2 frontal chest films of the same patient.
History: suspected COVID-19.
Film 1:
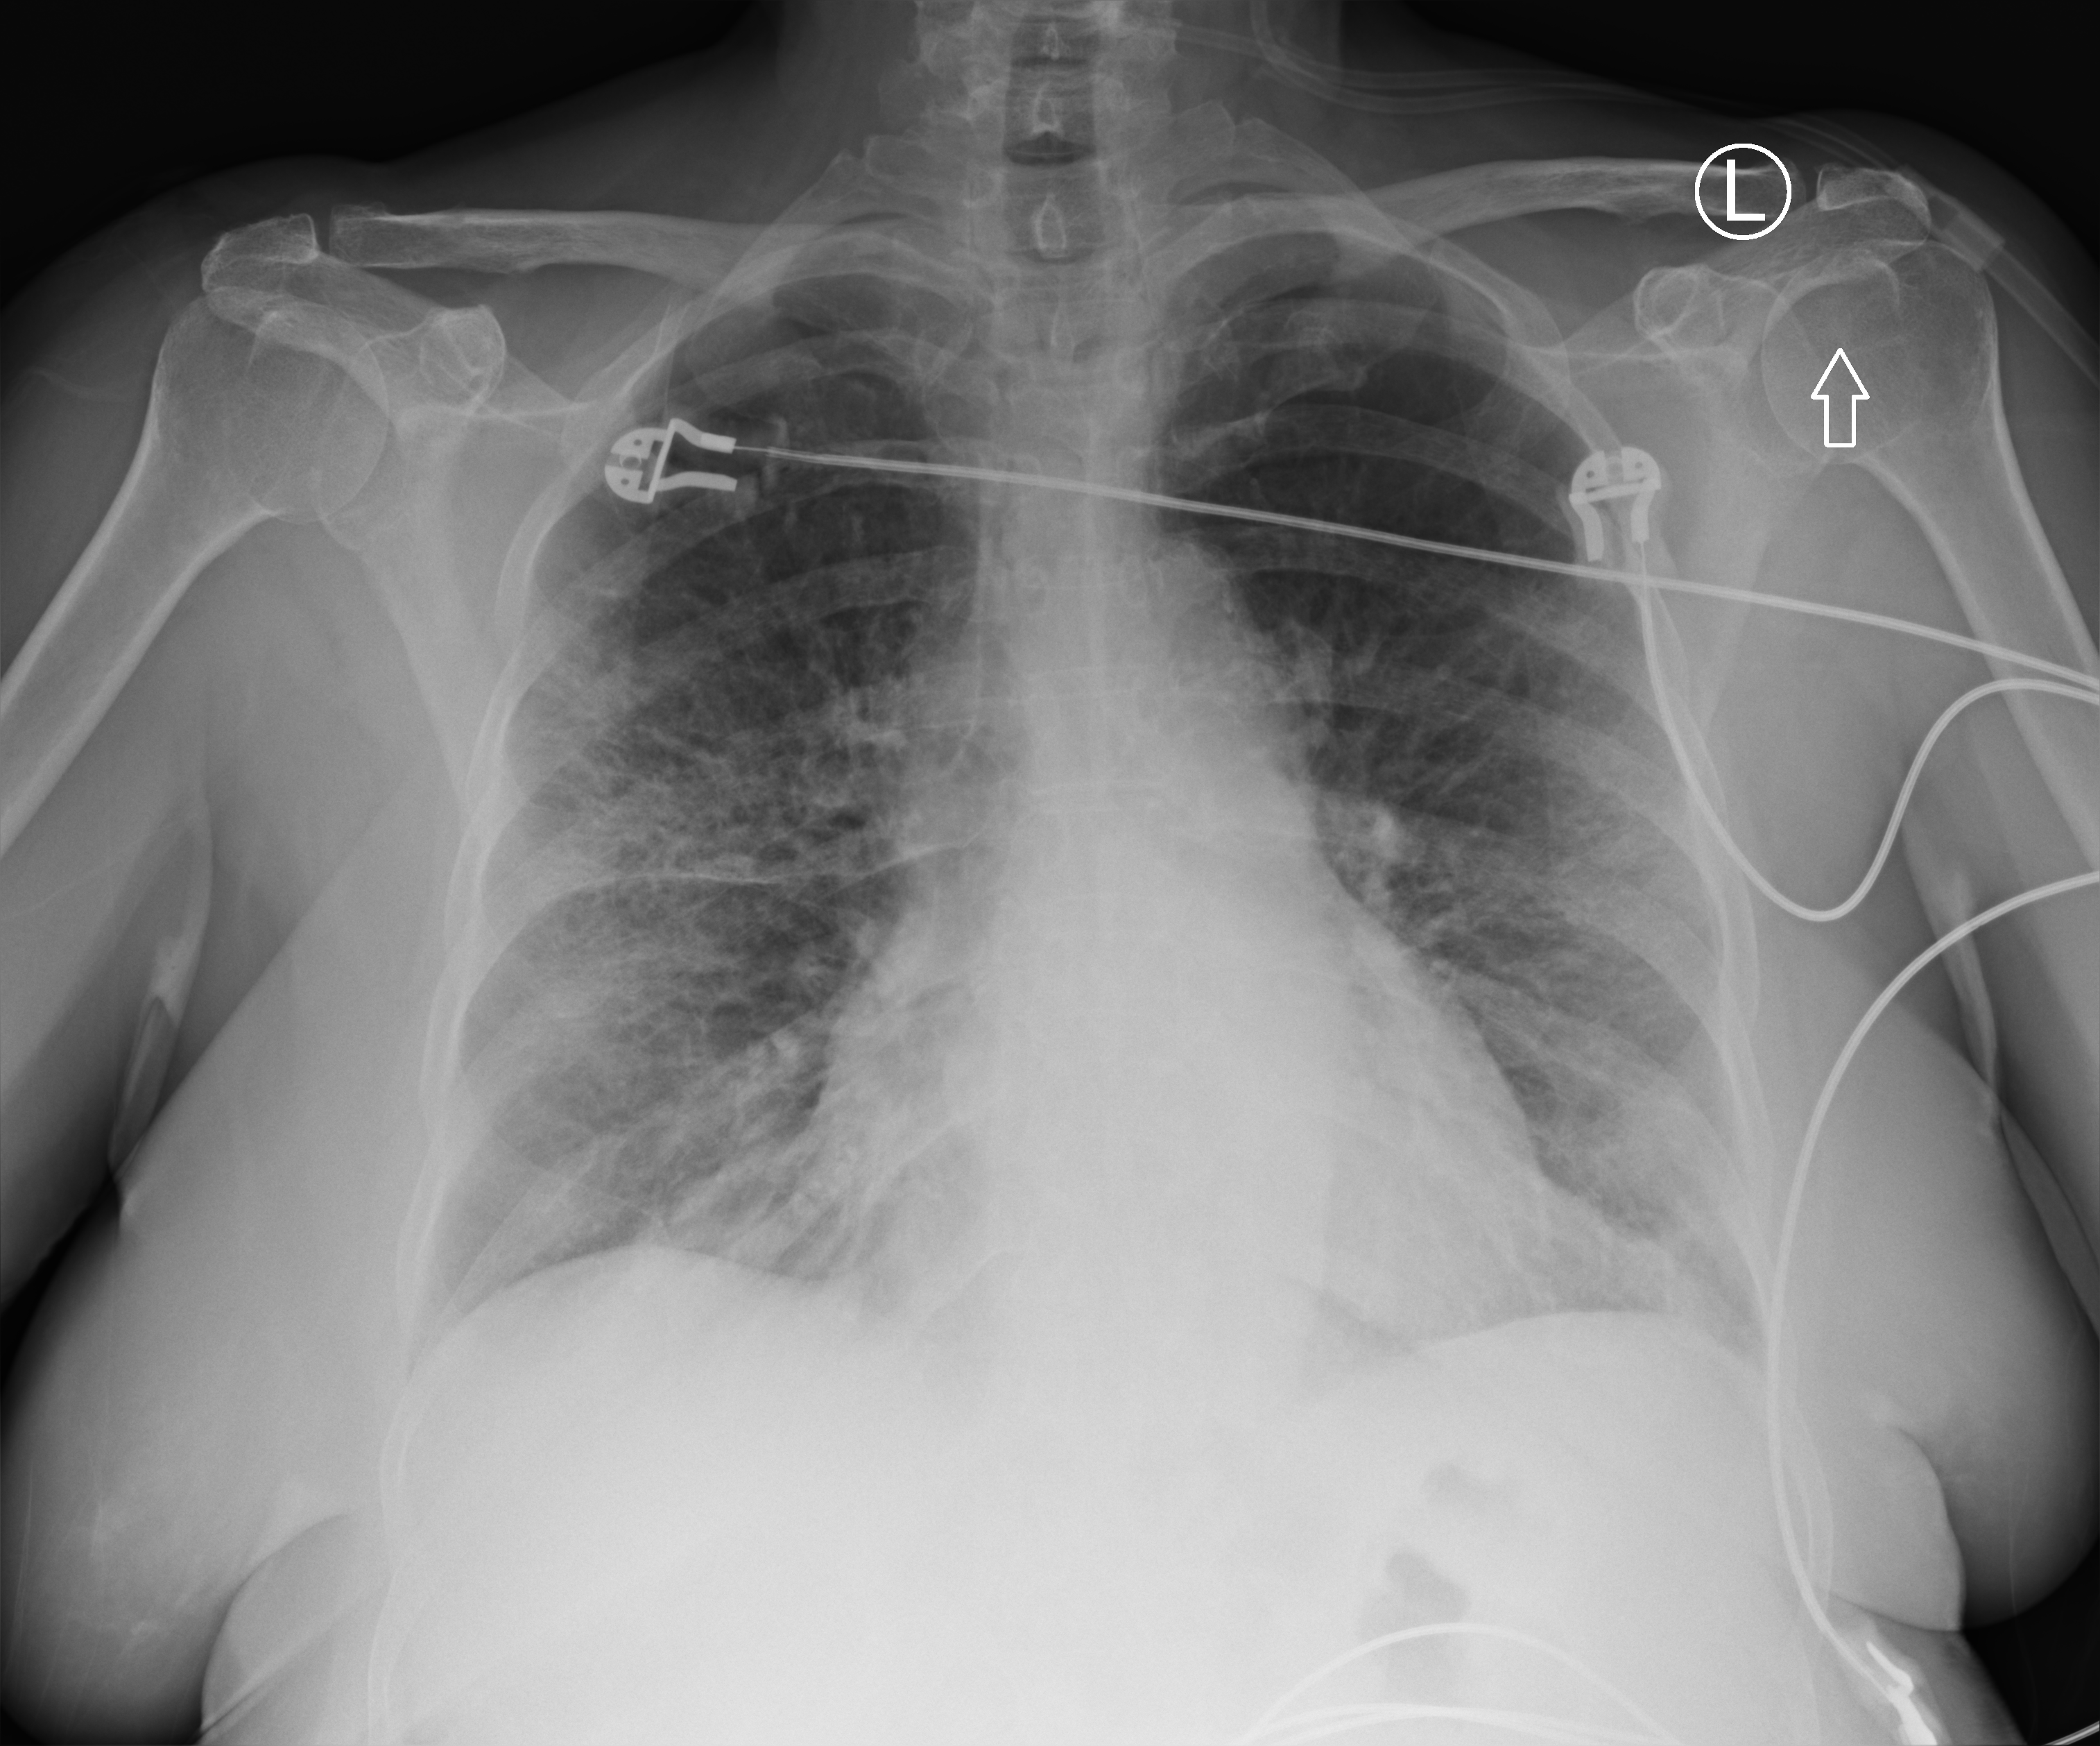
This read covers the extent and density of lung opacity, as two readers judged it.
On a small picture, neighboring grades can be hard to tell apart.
Right lung: mixed opacity, mostly ground-glass, involving 25–75% (readers differ). Left lung: ground-glass opacity, involving up to 50% (readers differ).
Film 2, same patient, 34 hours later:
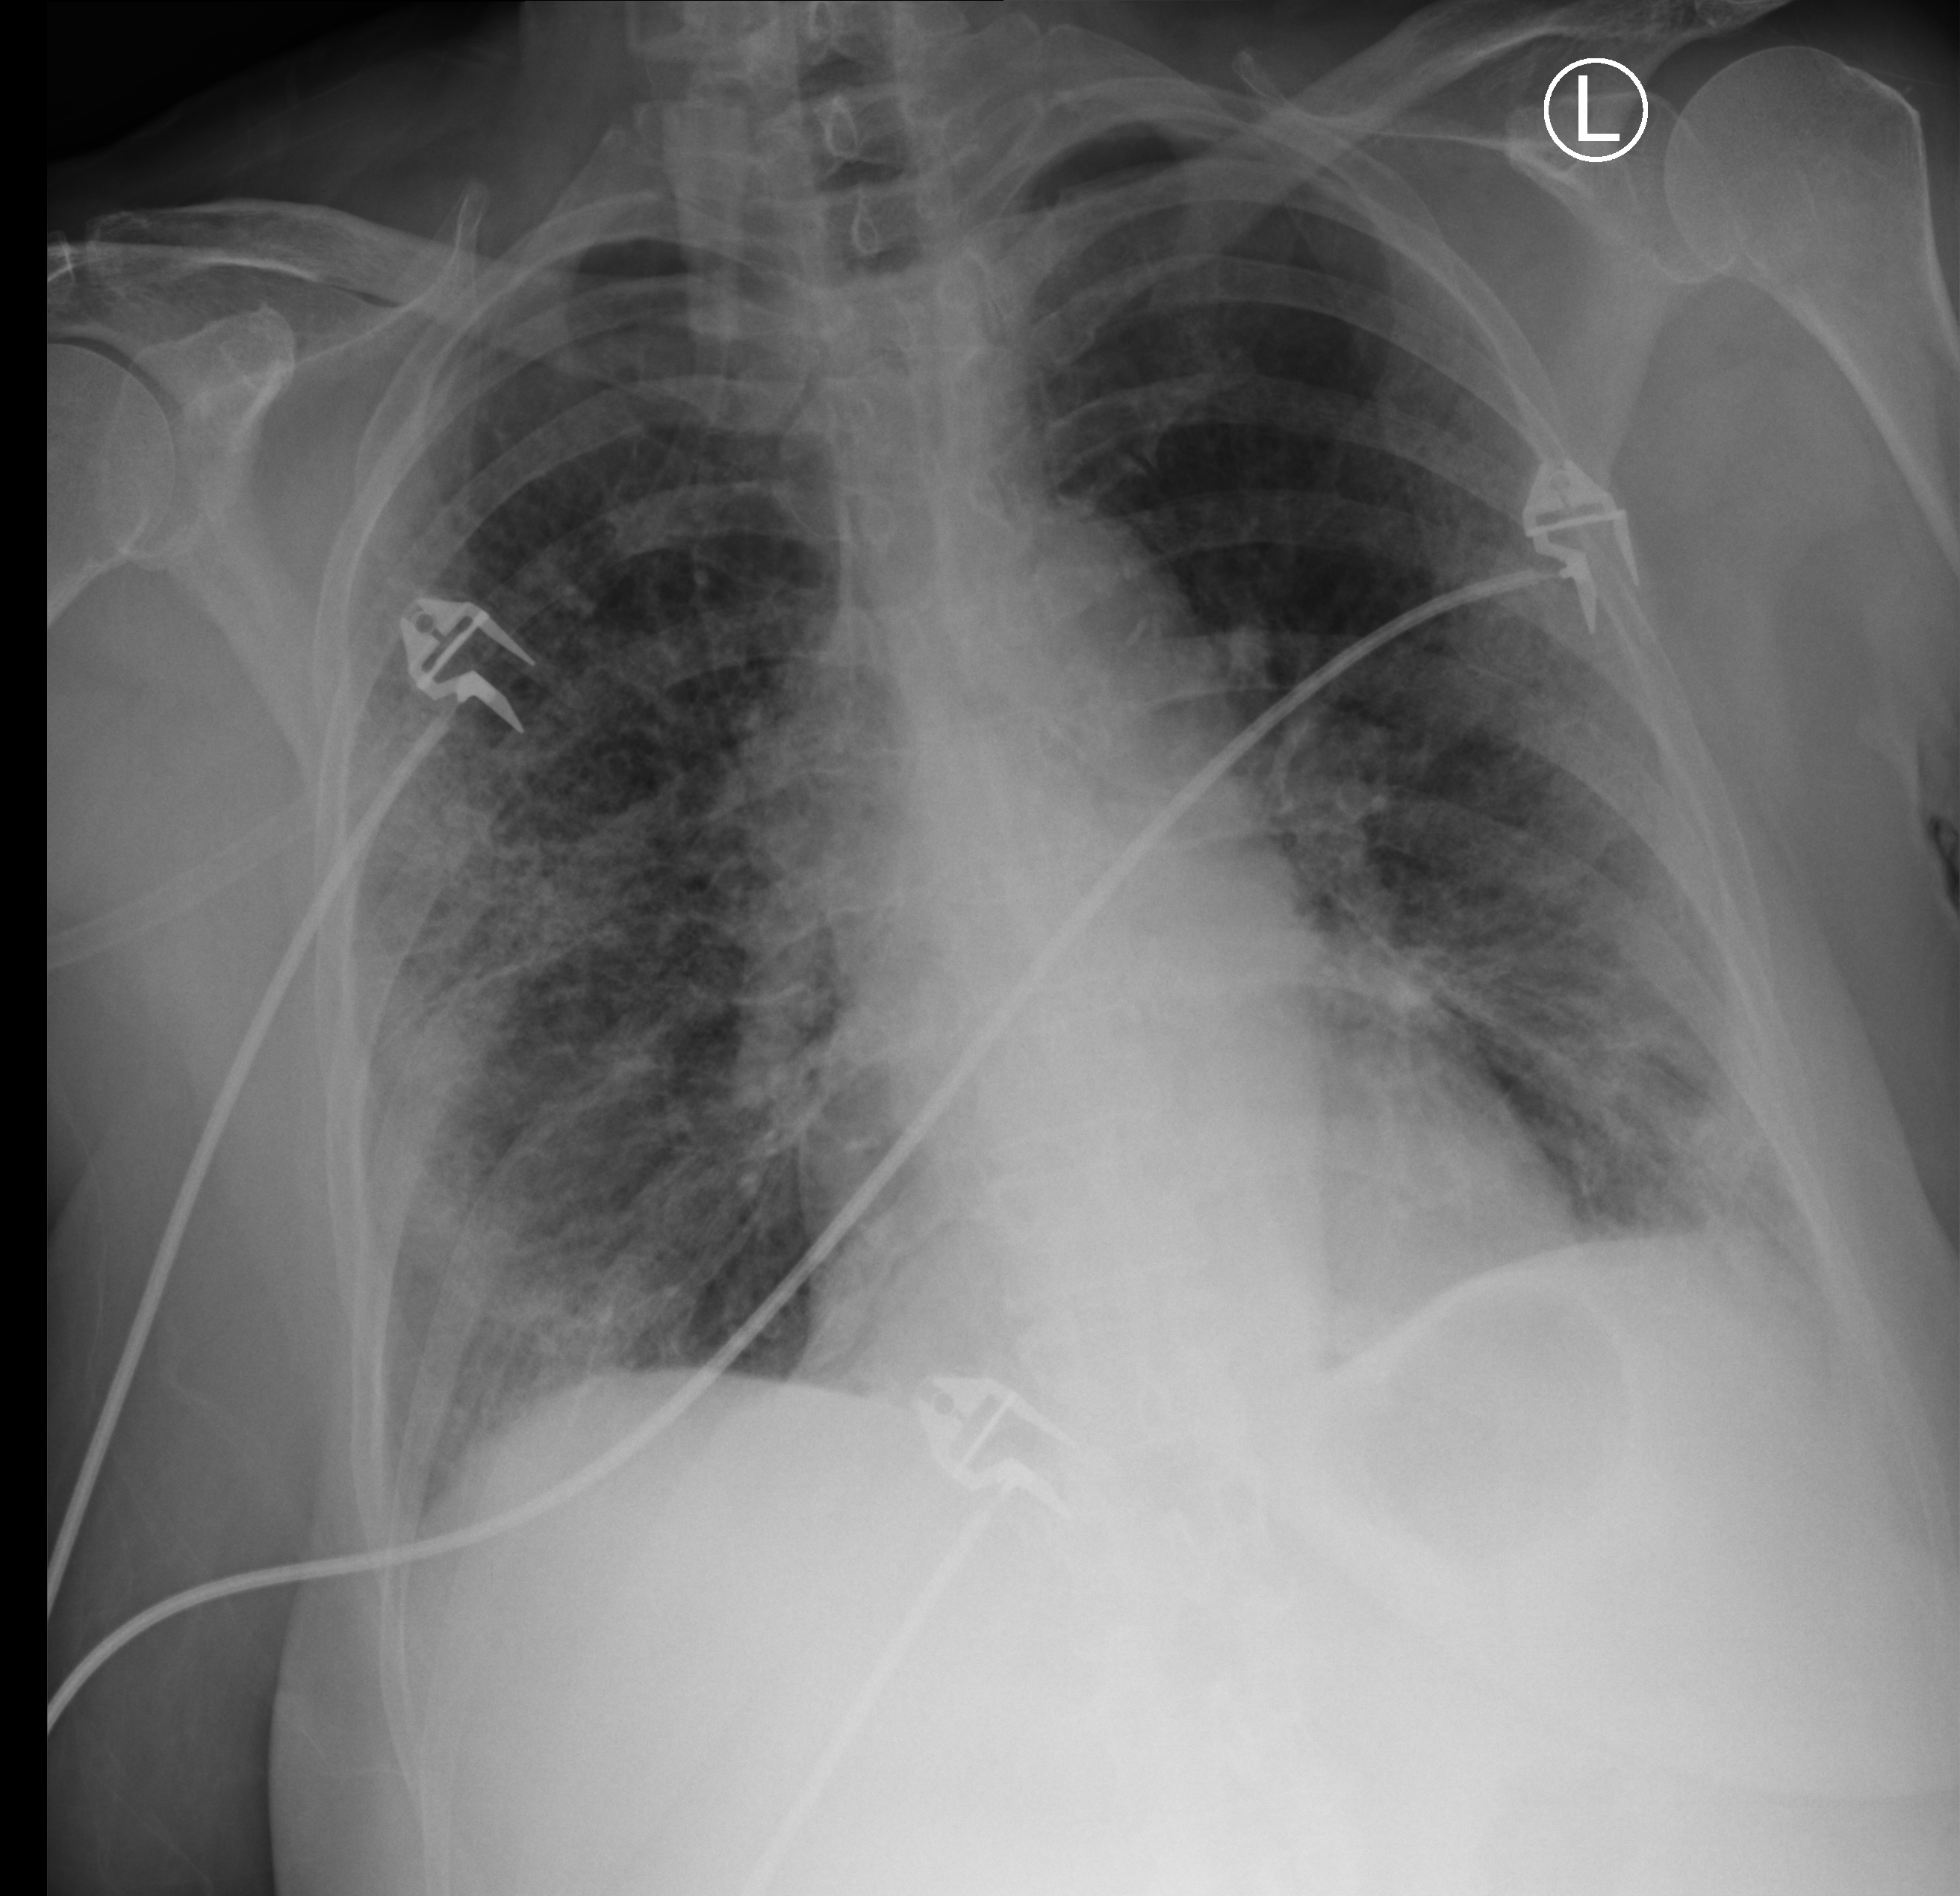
Right lung: one reader saw ground-glass opacity, involving 51–75%; the other saw mixed opacity, mostly ground-glass, involving over 75%. Left lung: one reader saw ground-glass opacity, involving 25–50%; the other saw mixed opacity, mostly ground-glass, involving 25–50%.
From the first film to the last, mean total extent rose from 4 to 5.5 of 8.